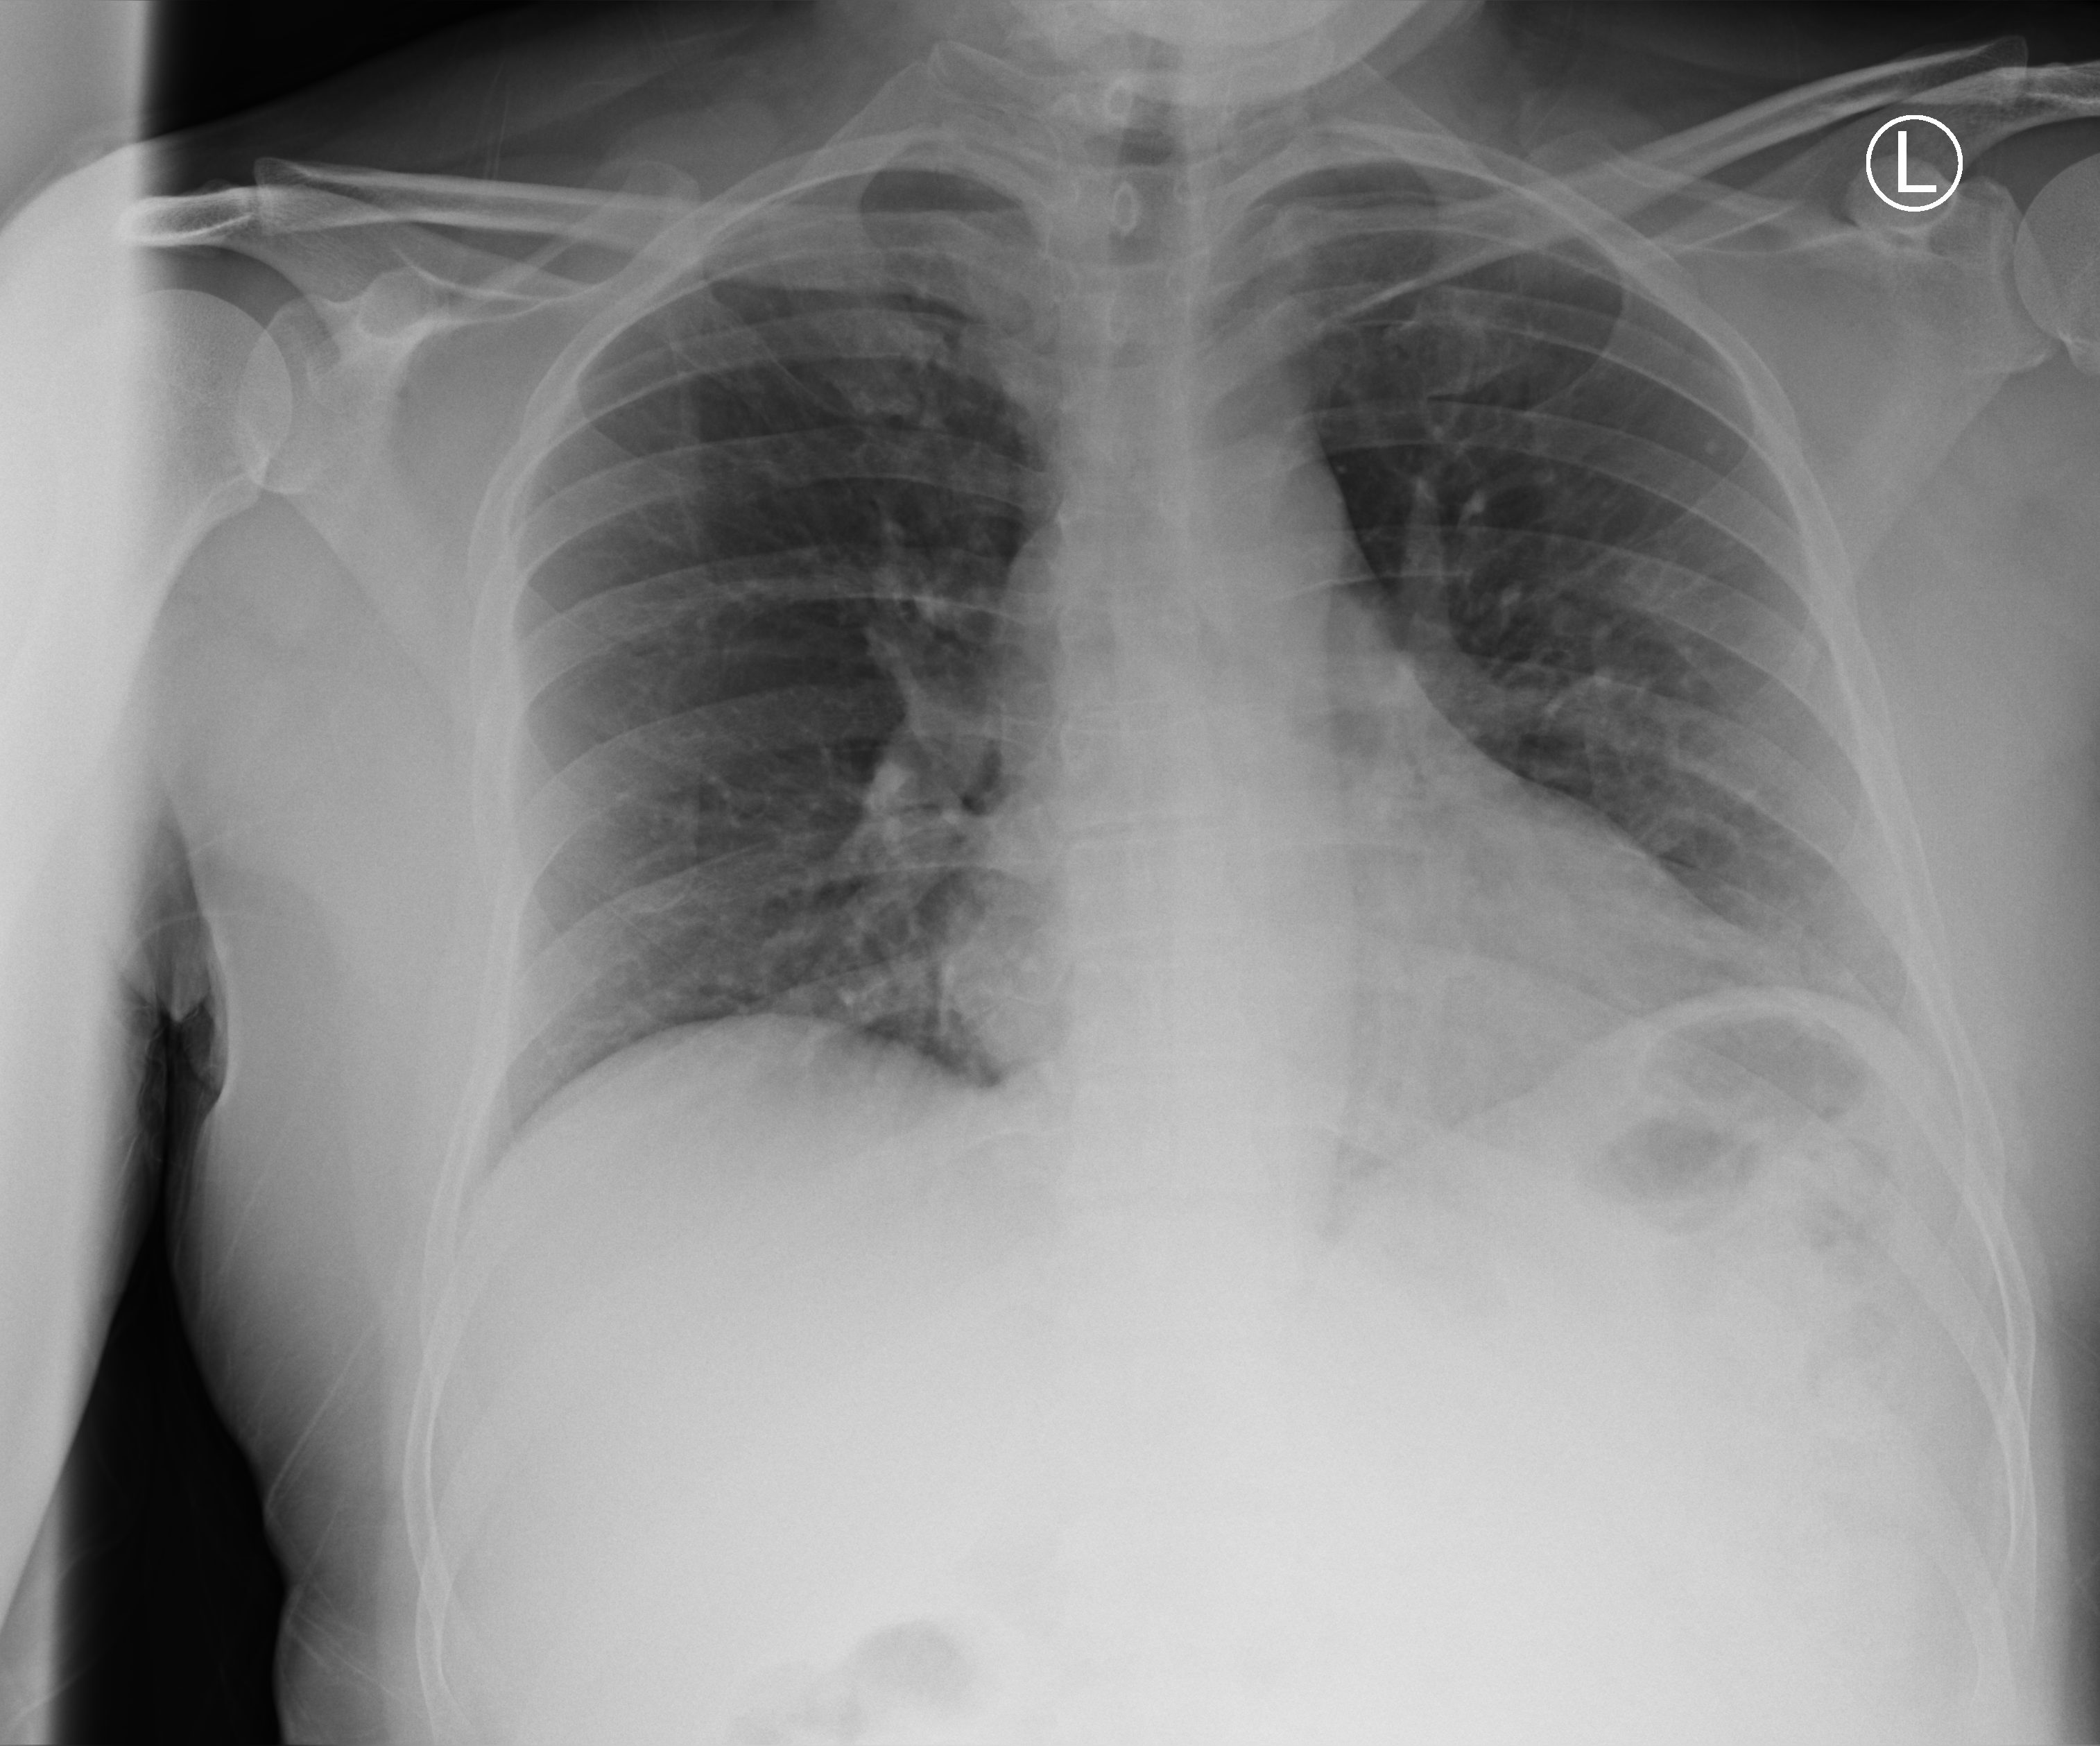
Frontal chest radiograph.
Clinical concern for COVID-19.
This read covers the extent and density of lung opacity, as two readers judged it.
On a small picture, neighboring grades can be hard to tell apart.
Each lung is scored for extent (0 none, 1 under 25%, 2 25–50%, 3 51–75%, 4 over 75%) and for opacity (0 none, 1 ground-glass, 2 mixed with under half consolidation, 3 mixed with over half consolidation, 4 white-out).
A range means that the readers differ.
Right lung extent 0, opacity 0; left lung extent 0–2, opacity 0–1. Mean totals: extent 1 of 8, opacity 0.5 of 8.